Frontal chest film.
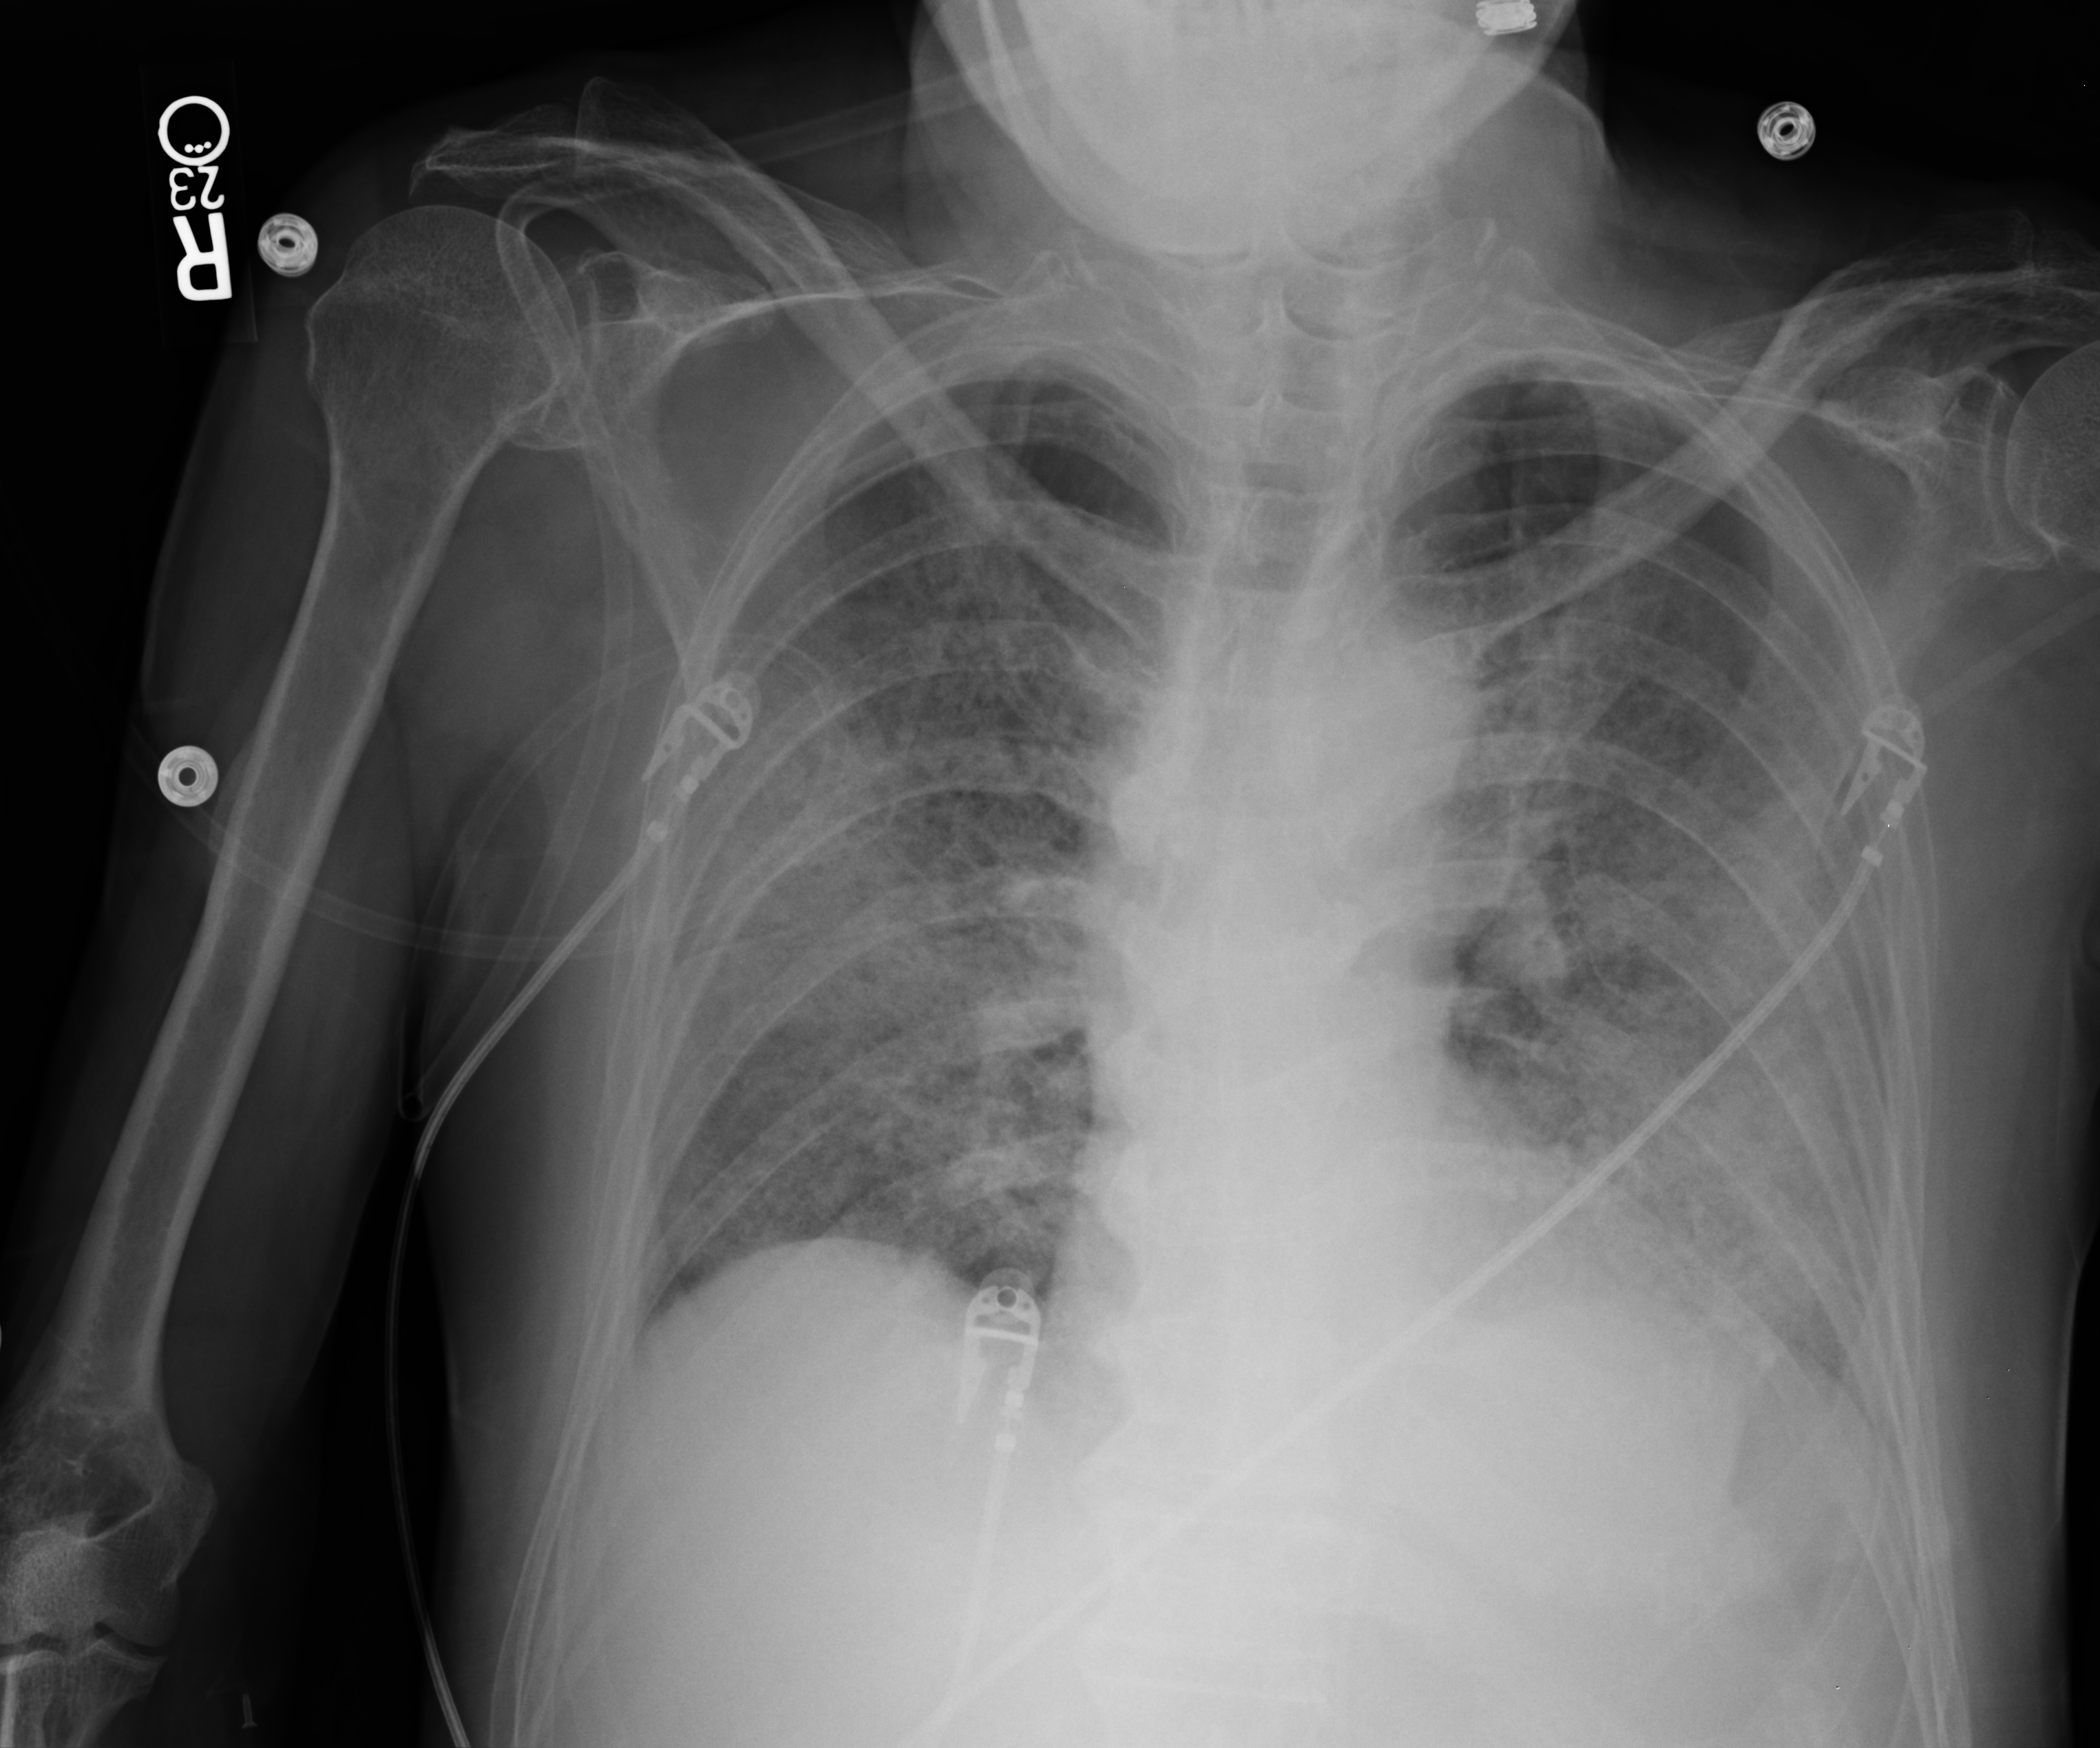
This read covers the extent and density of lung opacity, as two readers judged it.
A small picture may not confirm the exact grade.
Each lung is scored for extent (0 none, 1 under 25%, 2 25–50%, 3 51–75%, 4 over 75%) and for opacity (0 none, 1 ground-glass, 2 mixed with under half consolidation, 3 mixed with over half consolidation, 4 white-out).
Reader 1: extent right 4, left 4 (total 8); opacity right 3, left 2 (total 5).
Reader 2: extent right 3, left 3 (total 6); opacity right 3, left 3 (total 6).